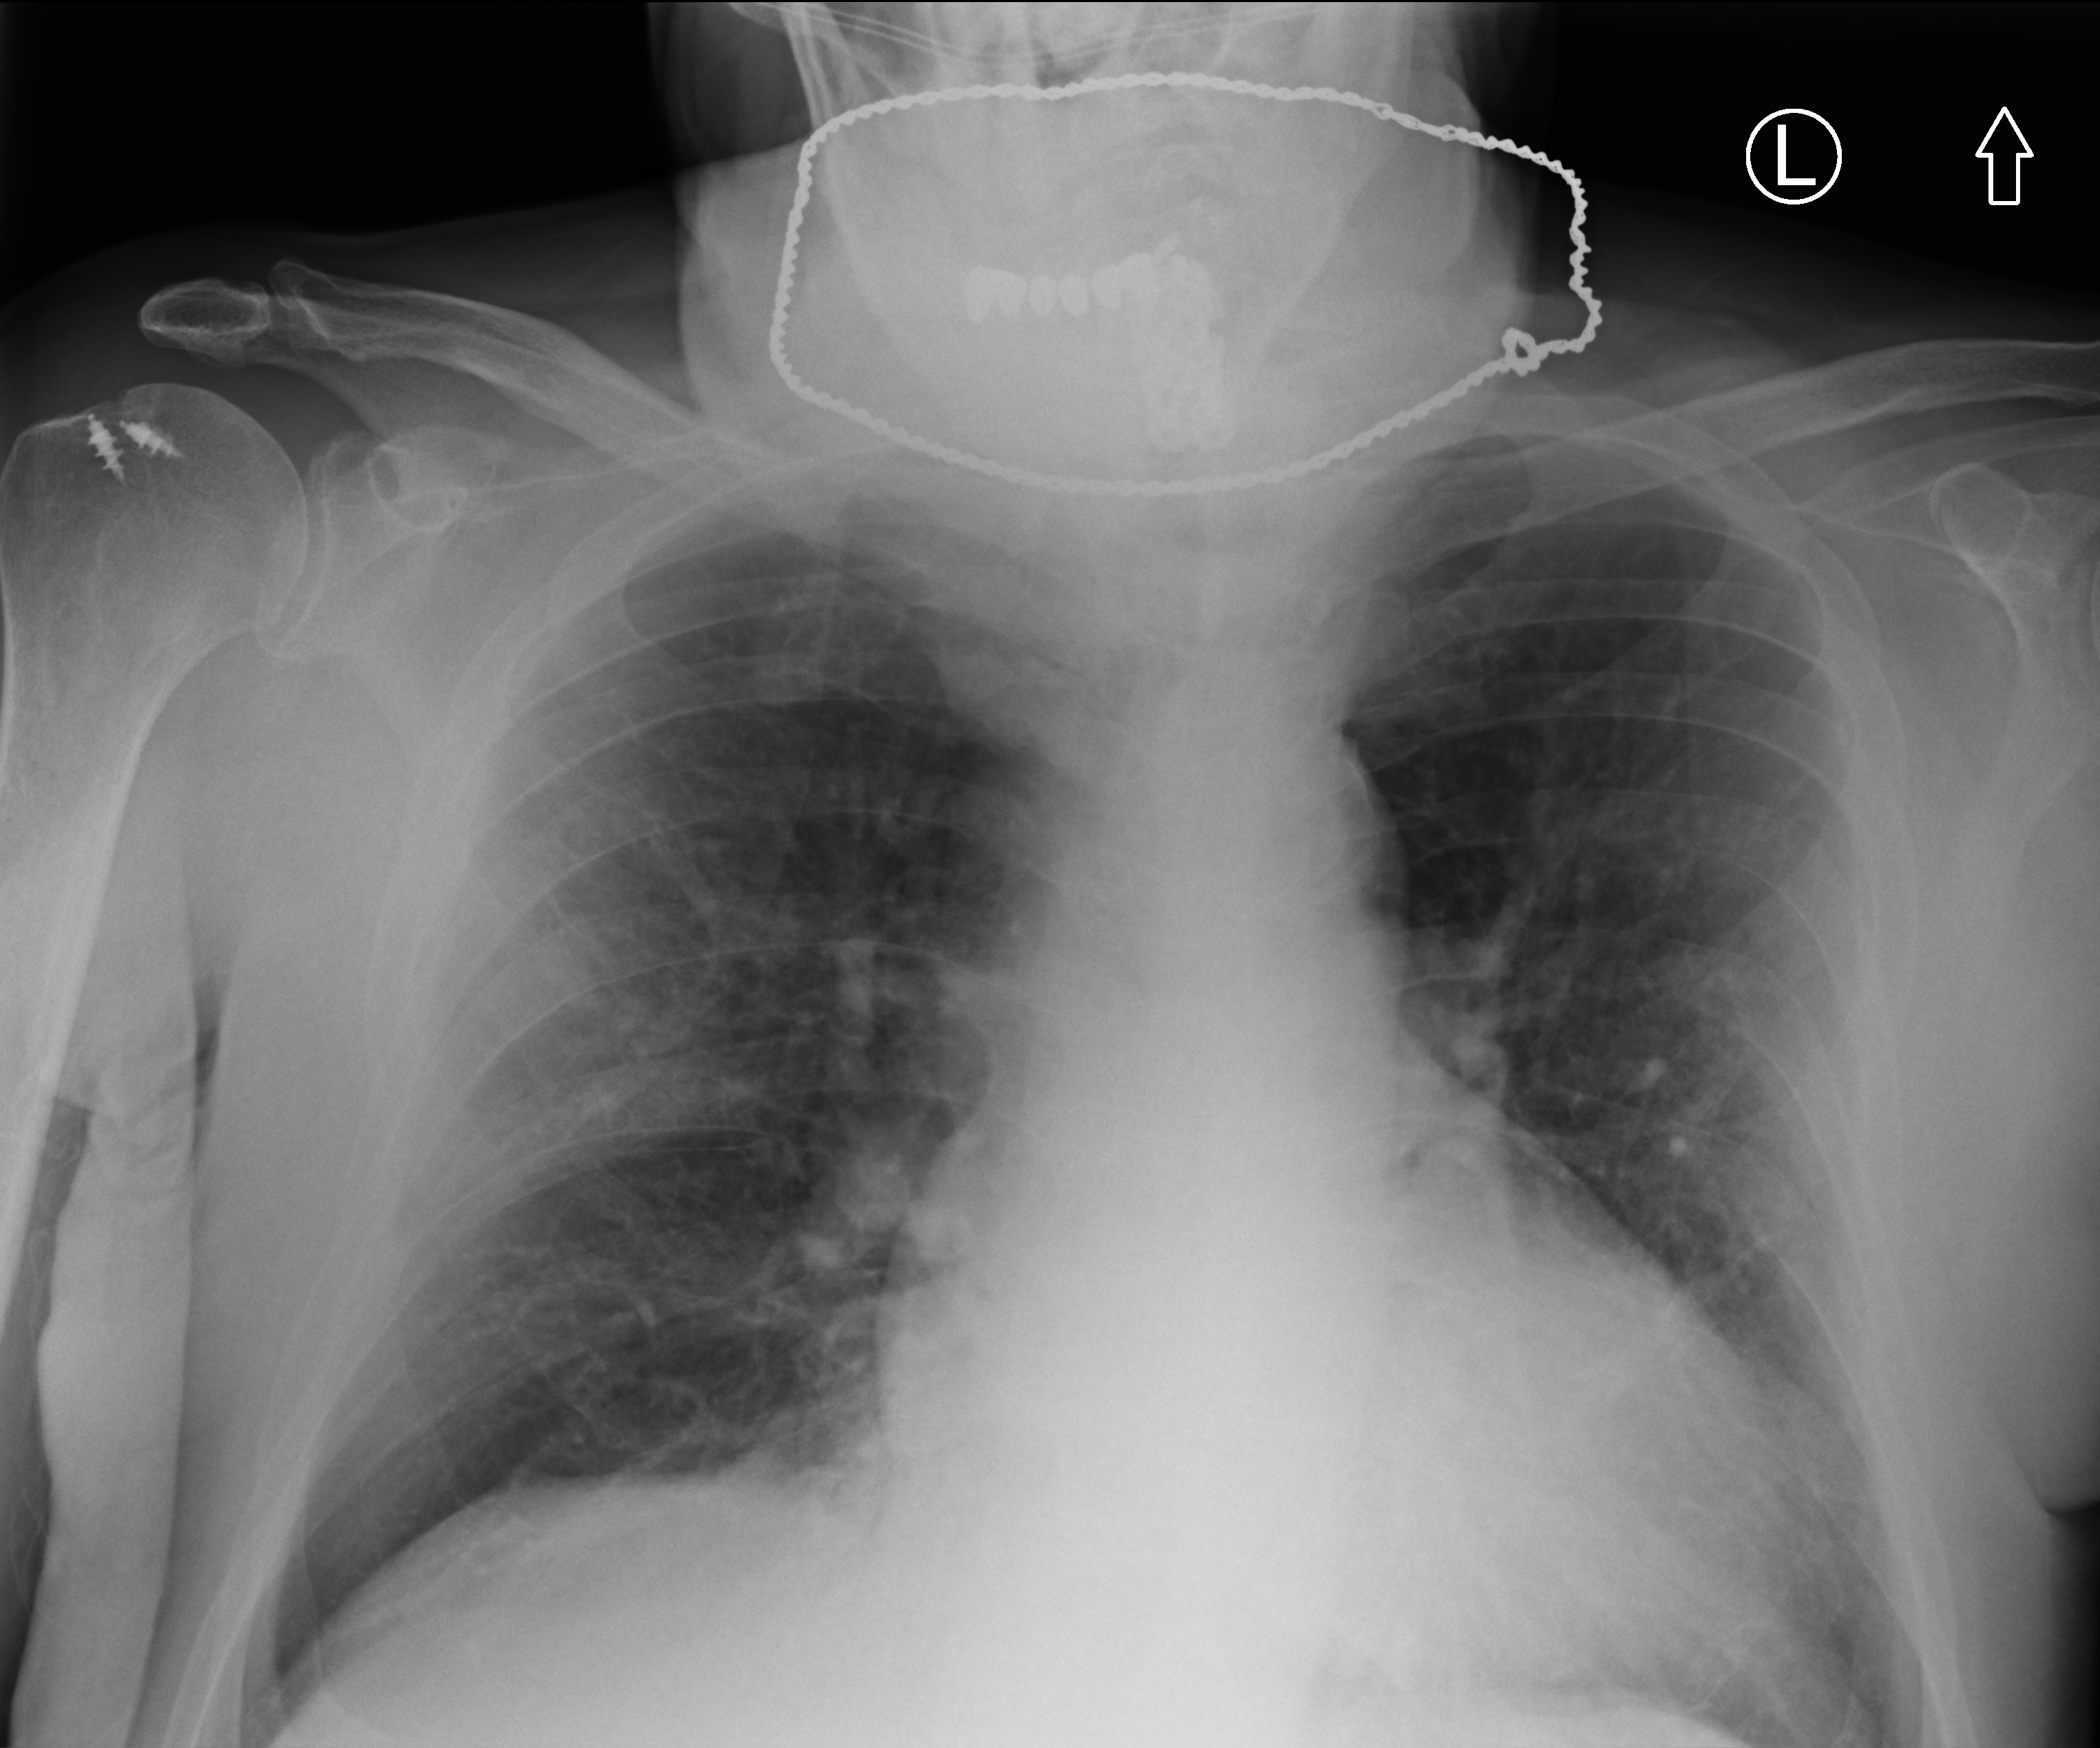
Frontal chest film.
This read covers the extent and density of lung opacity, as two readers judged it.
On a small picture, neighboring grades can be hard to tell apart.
Right lung: ground-glass opacity, involving under 25%. Left lung: ground-glass opacity, involving under 25%.